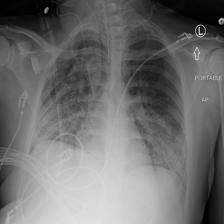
Chest X-ray, frontal view.
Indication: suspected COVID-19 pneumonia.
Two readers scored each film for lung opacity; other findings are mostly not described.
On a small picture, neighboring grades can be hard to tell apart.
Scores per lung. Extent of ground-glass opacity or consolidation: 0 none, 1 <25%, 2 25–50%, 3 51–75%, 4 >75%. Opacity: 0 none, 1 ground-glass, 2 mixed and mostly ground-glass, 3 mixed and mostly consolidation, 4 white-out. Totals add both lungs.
Reader 1: extent right 4, left 2 (total 6); opacity right 1, left 1 (total 2).
Reader 2: extent right 4, left 2 (total 6); opacity right 2, left 2 (total 4).